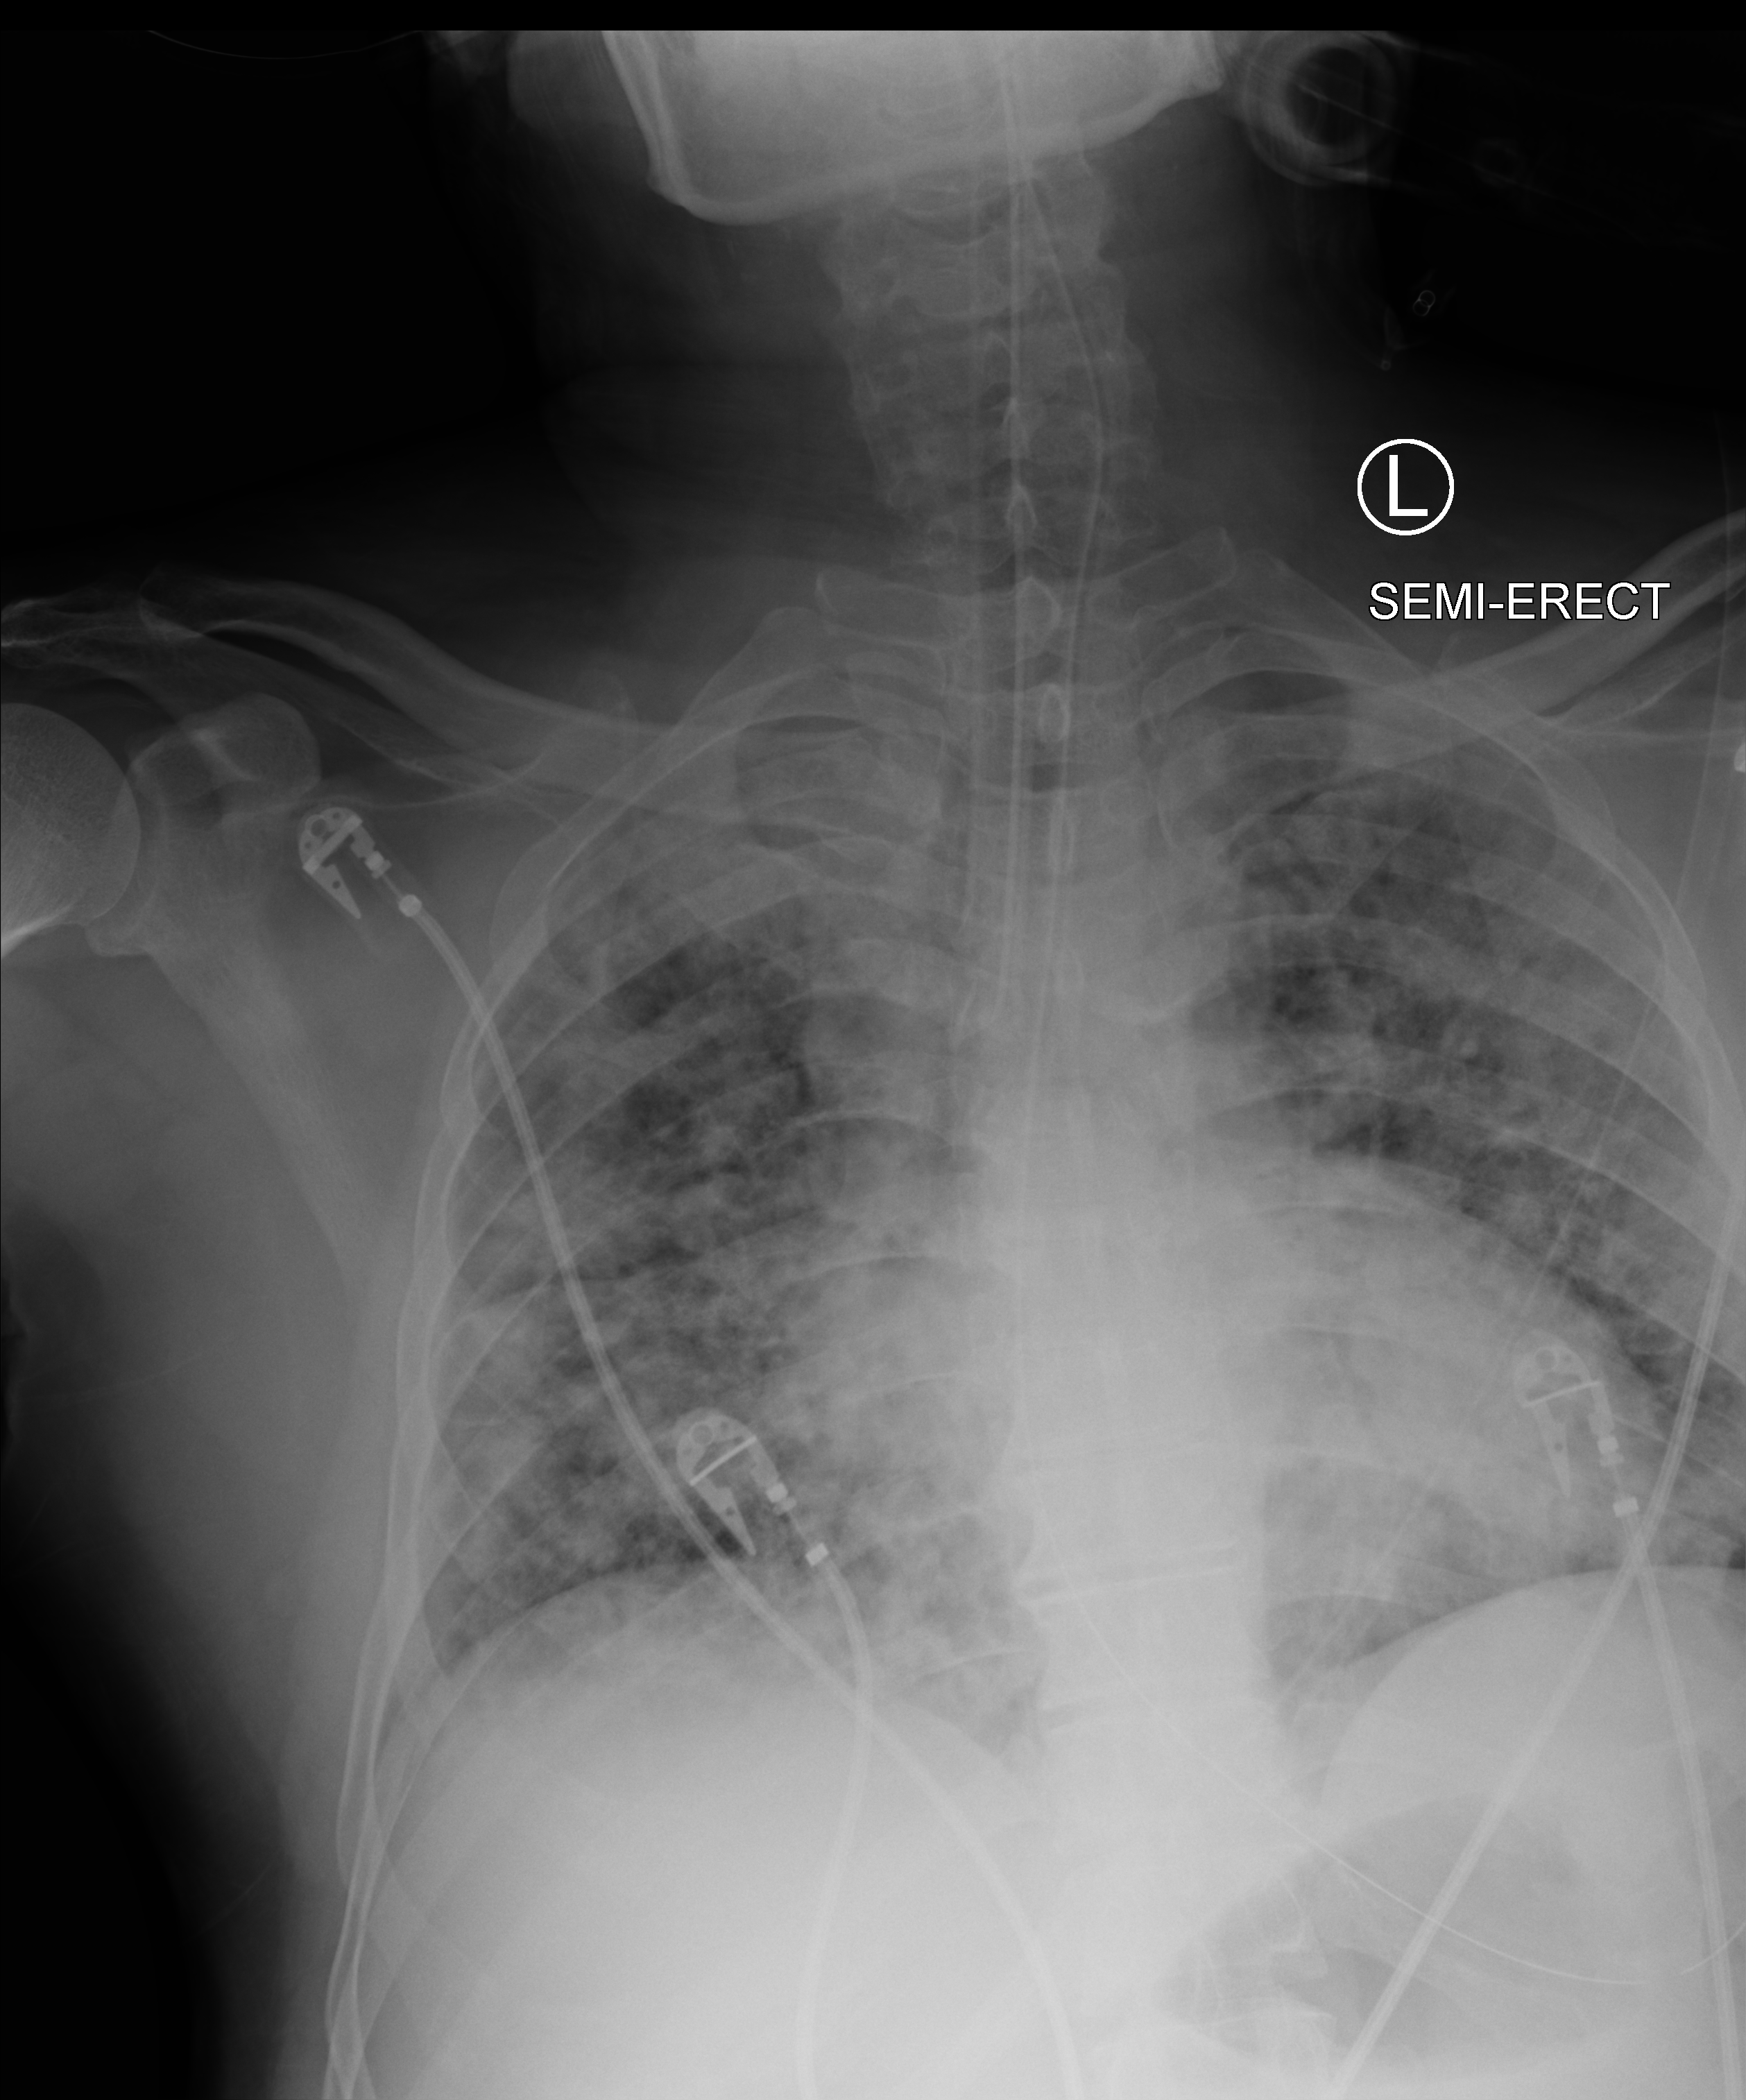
Frontal chest radiograph.
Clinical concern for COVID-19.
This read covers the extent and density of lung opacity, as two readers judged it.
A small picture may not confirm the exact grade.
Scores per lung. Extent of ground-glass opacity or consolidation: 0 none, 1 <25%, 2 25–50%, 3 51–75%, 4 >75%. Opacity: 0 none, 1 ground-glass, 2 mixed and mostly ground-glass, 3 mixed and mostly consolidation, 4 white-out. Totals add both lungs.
{"reads": [{"right_extent": 4, "right_opacity": 3, "left_extent": 4, "left_opacity": 3}, {"right_extent": 4, "right_opacity": 3, "left_extent": 4, "left_opacity": 3}]}